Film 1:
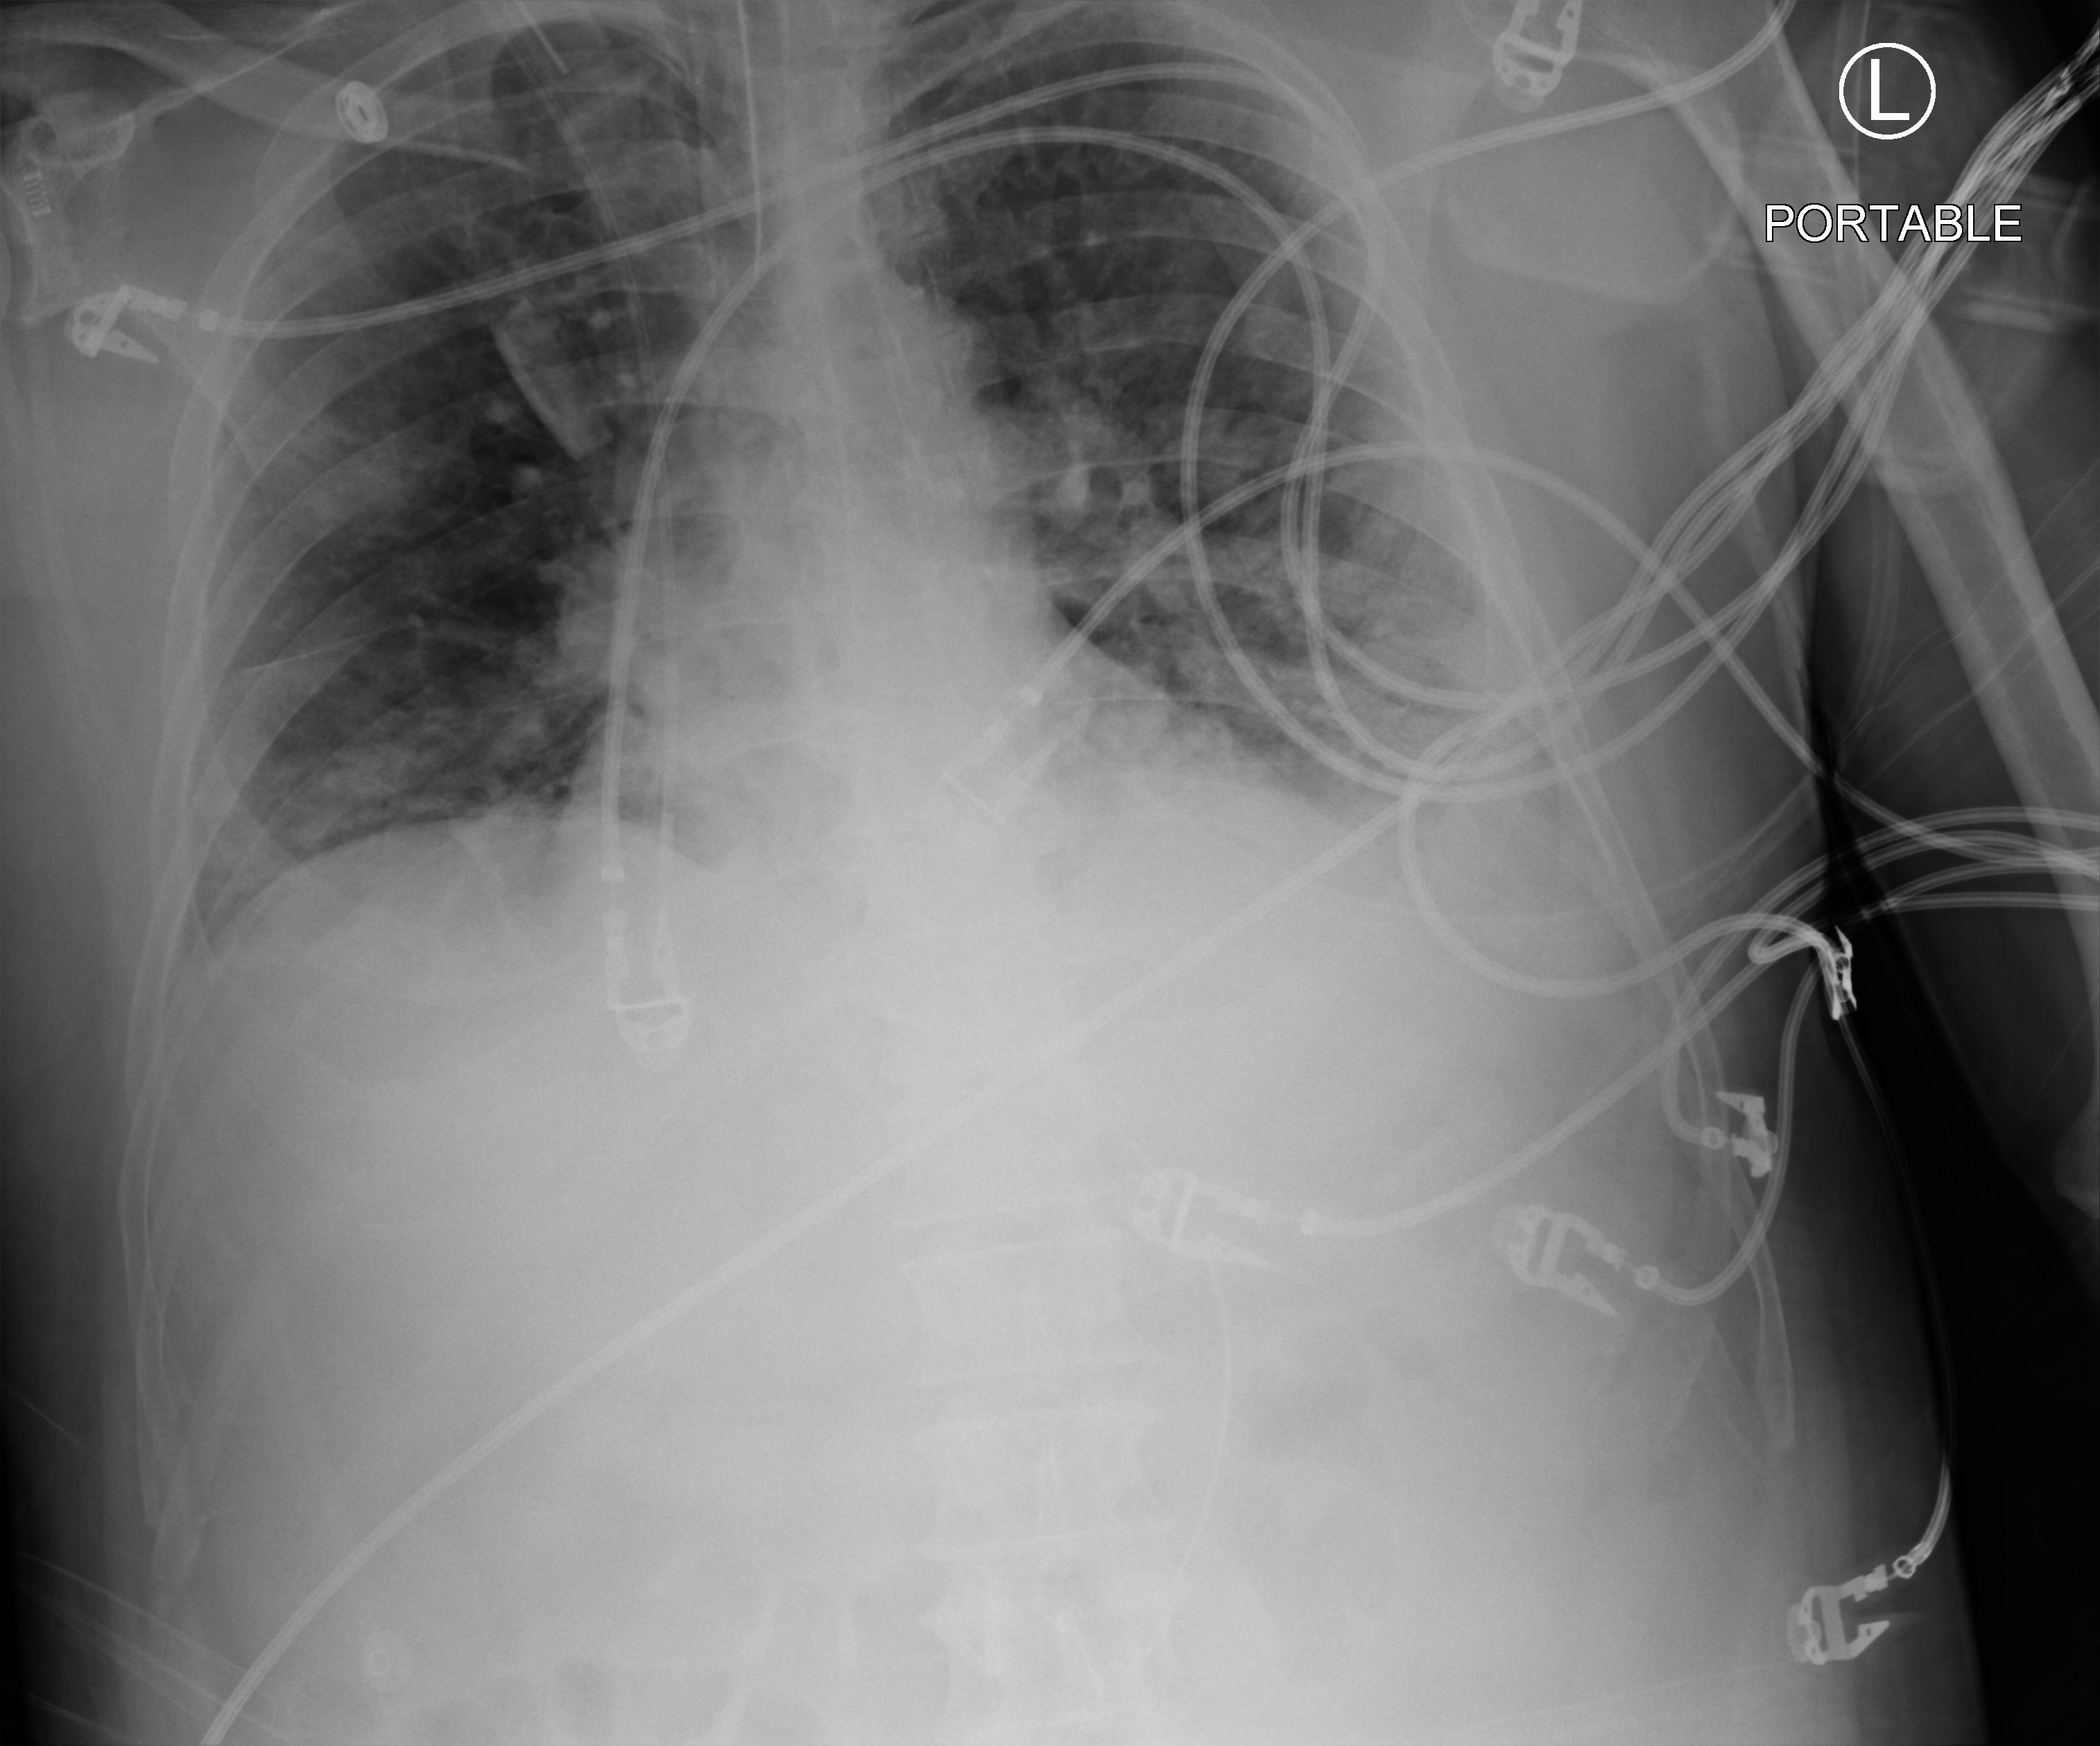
Chest X-ray, frontal view.
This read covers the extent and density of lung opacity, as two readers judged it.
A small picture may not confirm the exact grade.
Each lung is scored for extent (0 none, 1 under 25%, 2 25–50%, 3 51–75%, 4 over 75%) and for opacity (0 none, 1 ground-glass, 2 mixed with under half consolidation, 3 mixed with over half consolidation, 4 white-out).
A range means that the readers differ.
Right lung extent 2–3, opacity 1–2; left lung extent 2–3, opacity 2. Mean totals: extent 5 of 8, opacity 3.5 of 8.
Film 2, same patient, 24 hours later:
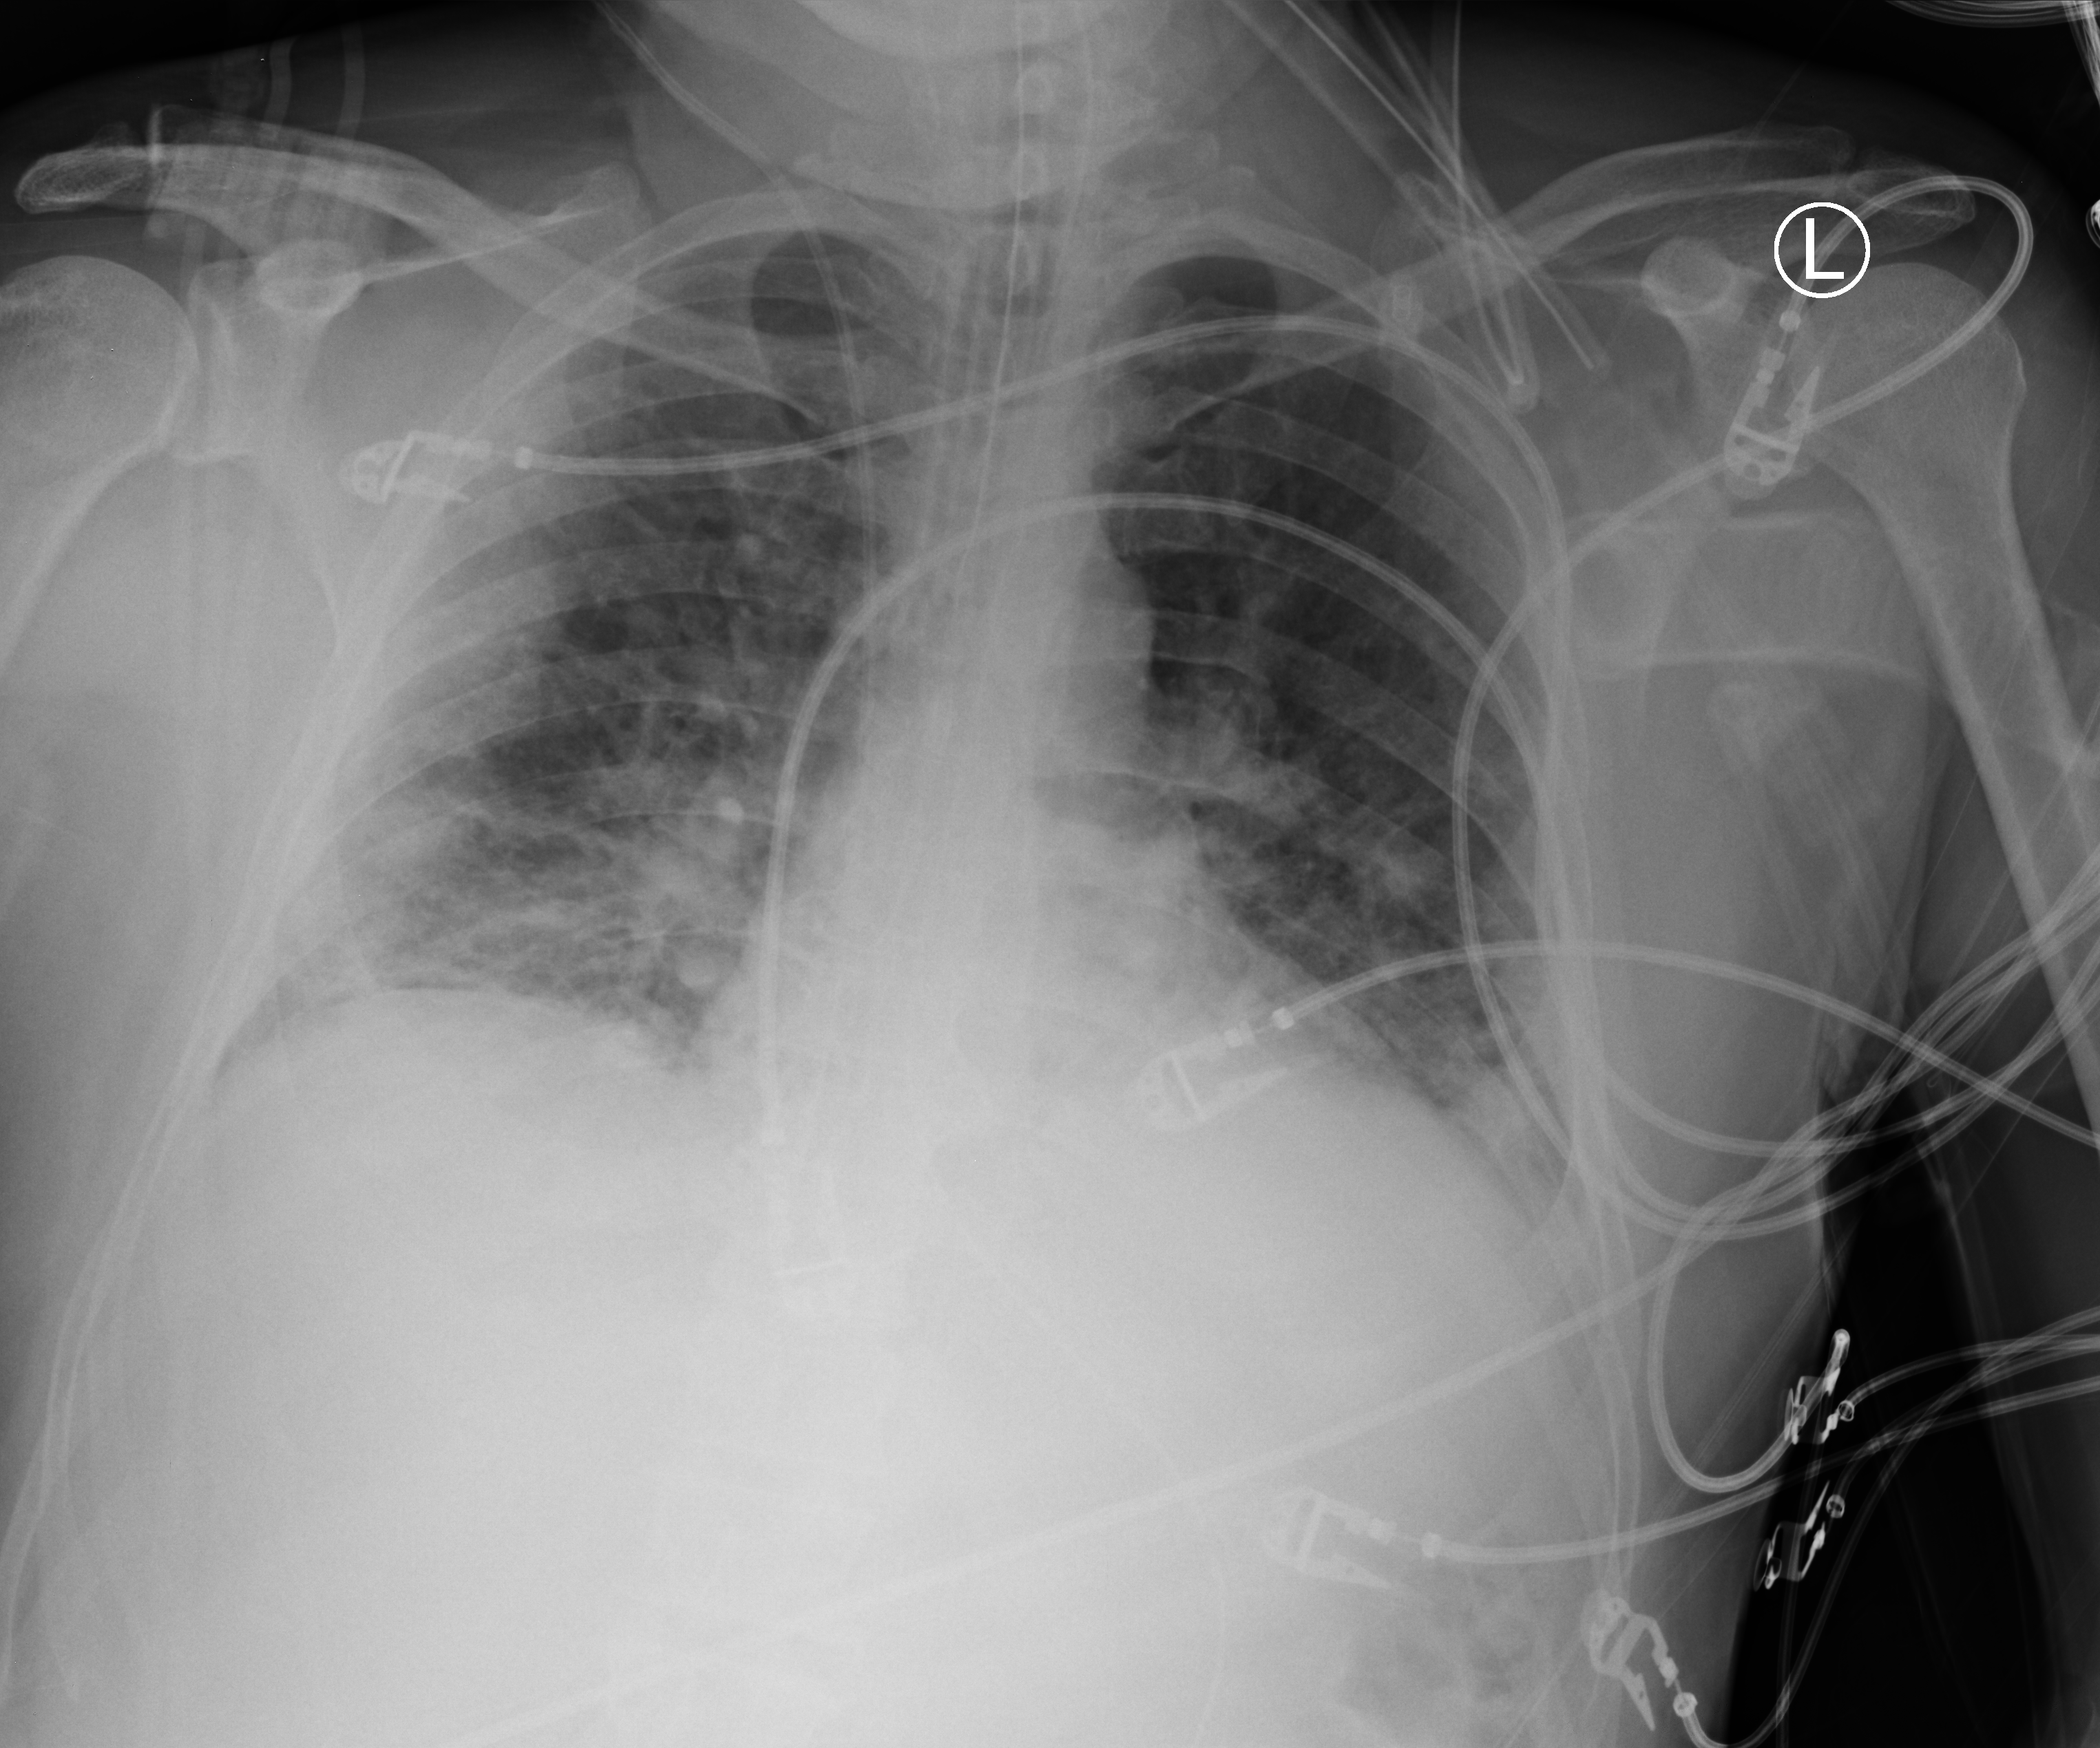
Right lung extent 2–4, opacity 1–2; left lung extent 2, opacity 2. Mean totals: extent 5 of 8, opacity 3.5 of 8.
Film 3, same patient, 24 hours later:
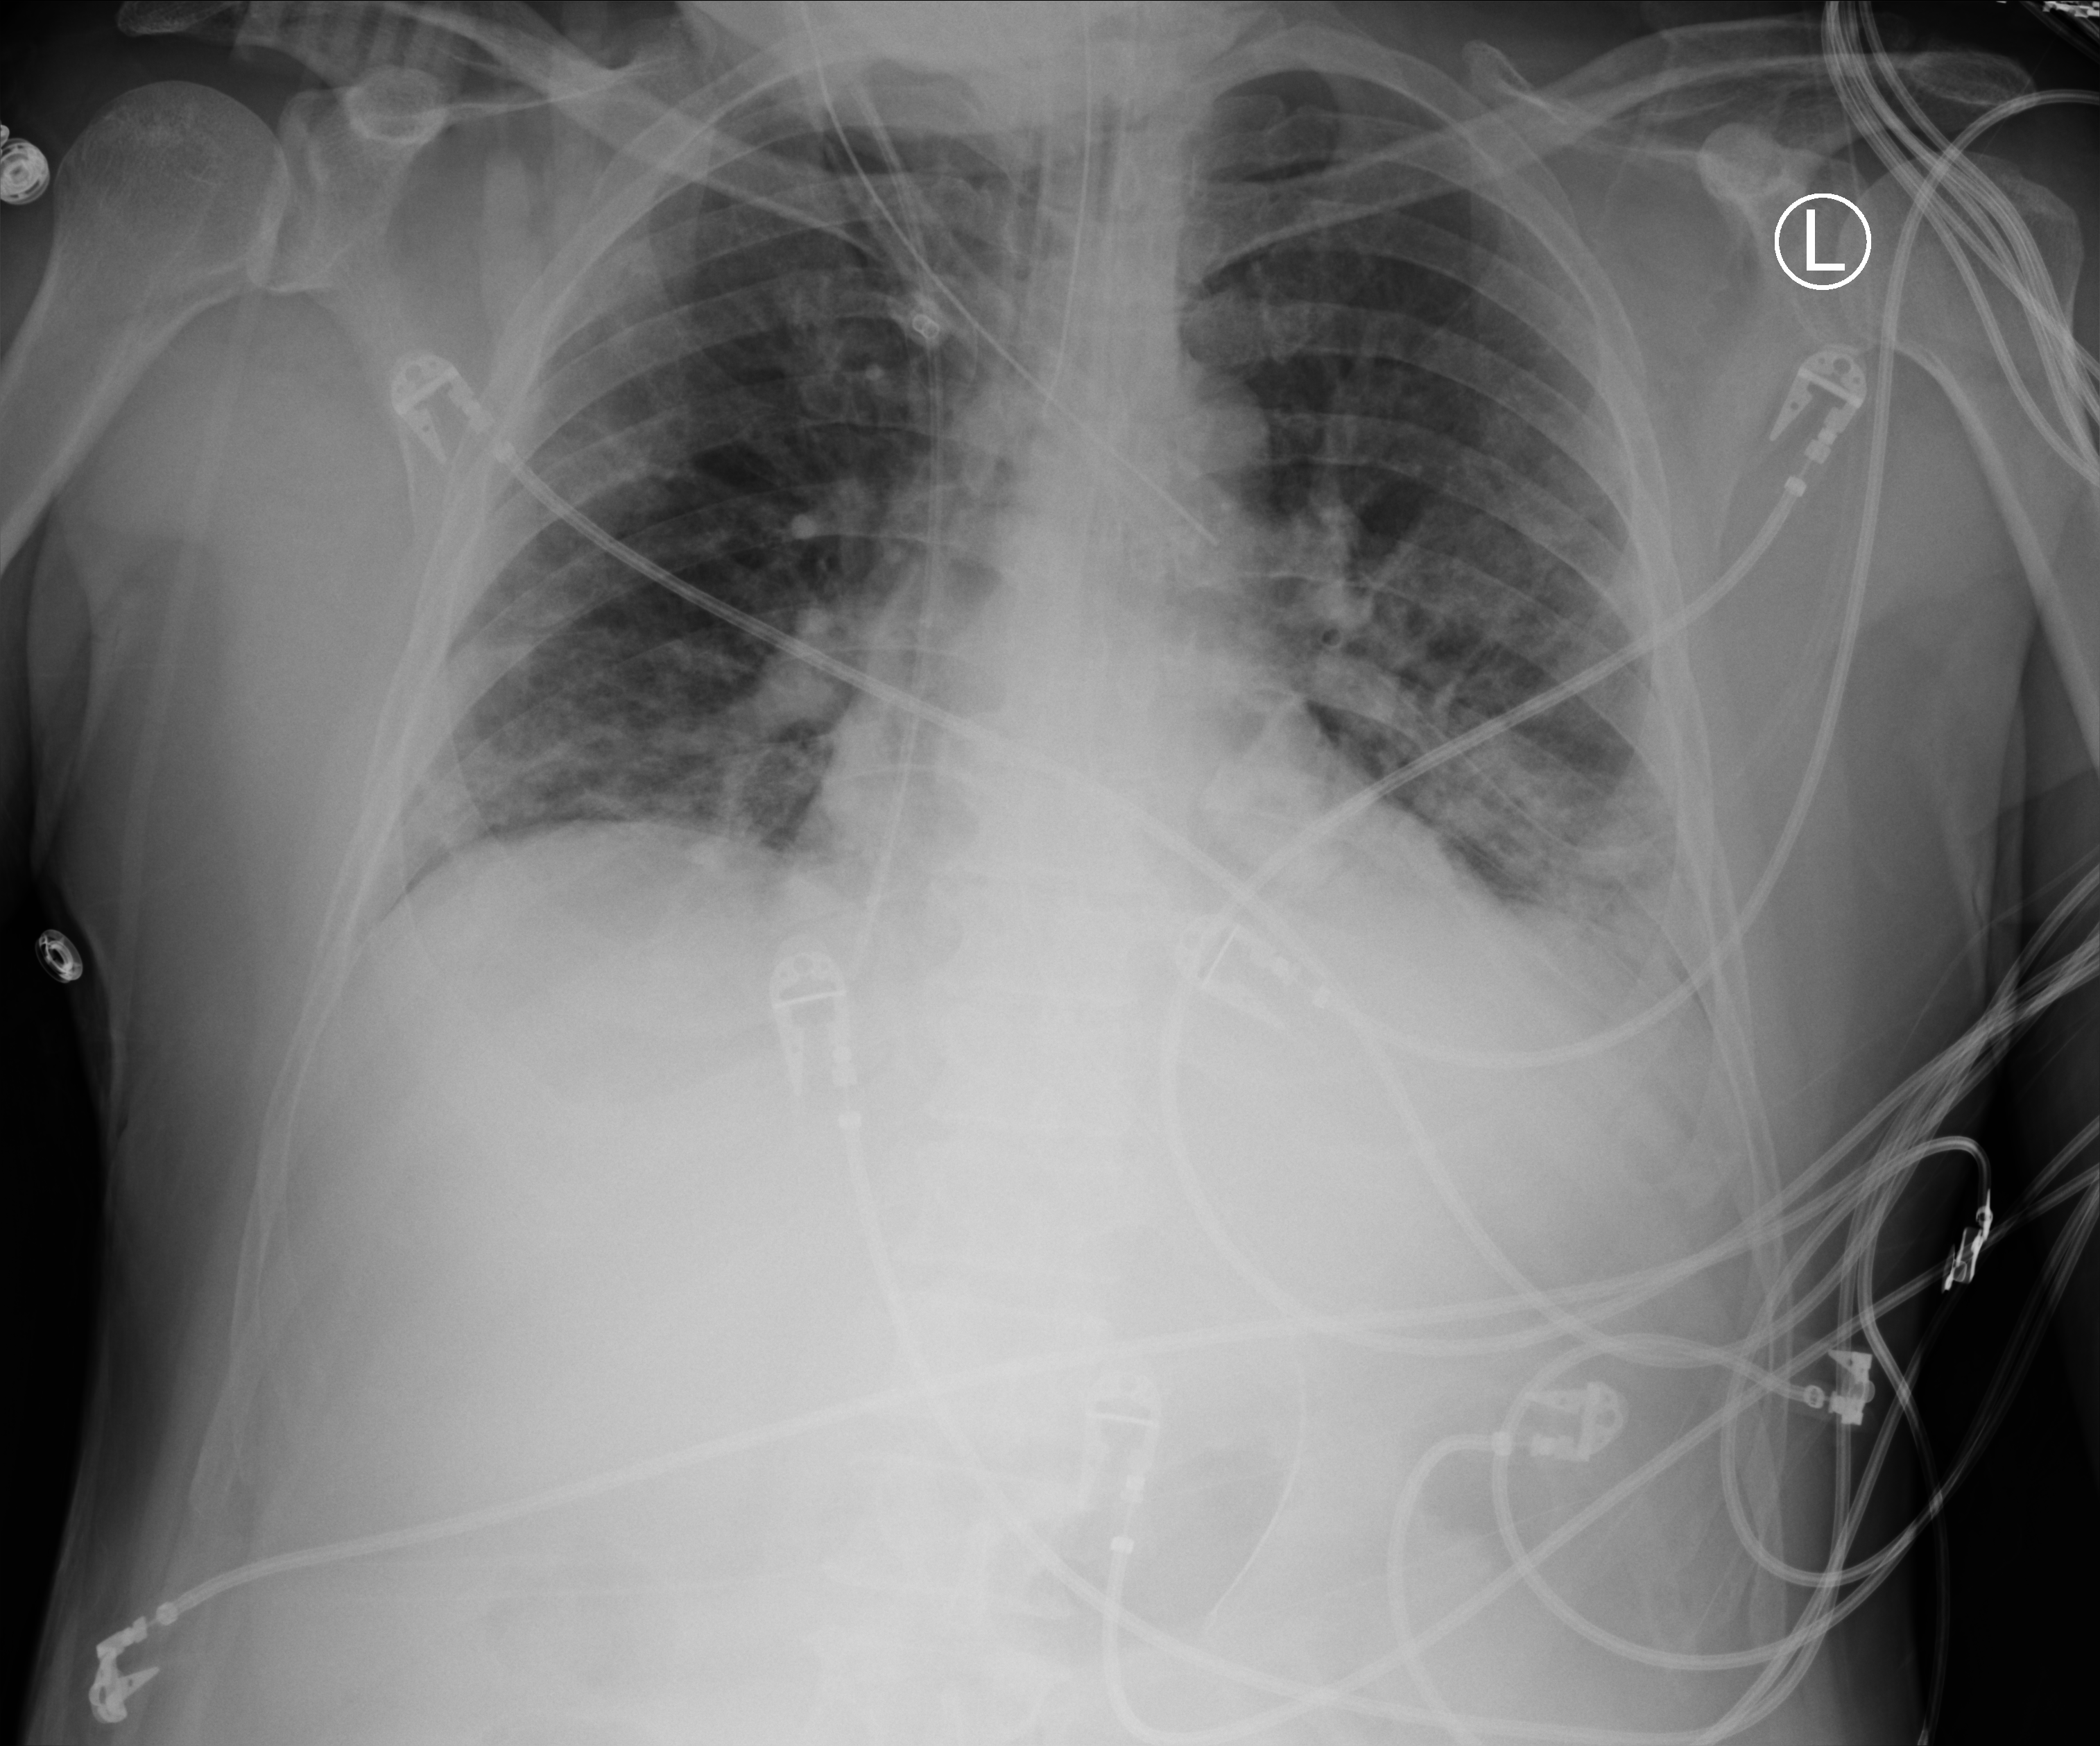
Right lung extent 1–2, opacity 1; left lung extent 1–2, opacity 1–2. Mean totals: extent 3 of 8, opacity 2.5 of 8.
From the first film to the last, mean total extent fell from 5 to 3 of 8.